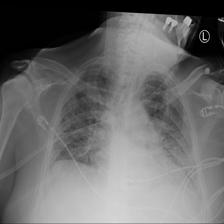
Frontal chest radiograph.
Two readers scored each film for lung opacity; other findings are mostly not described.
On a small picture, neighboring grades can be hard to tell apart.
Right lung: ground-glass opacity, involving 25–75% (readers differ). Left lung: mixed opacity, mostly consolidation, involving 25–75% (readers differ).